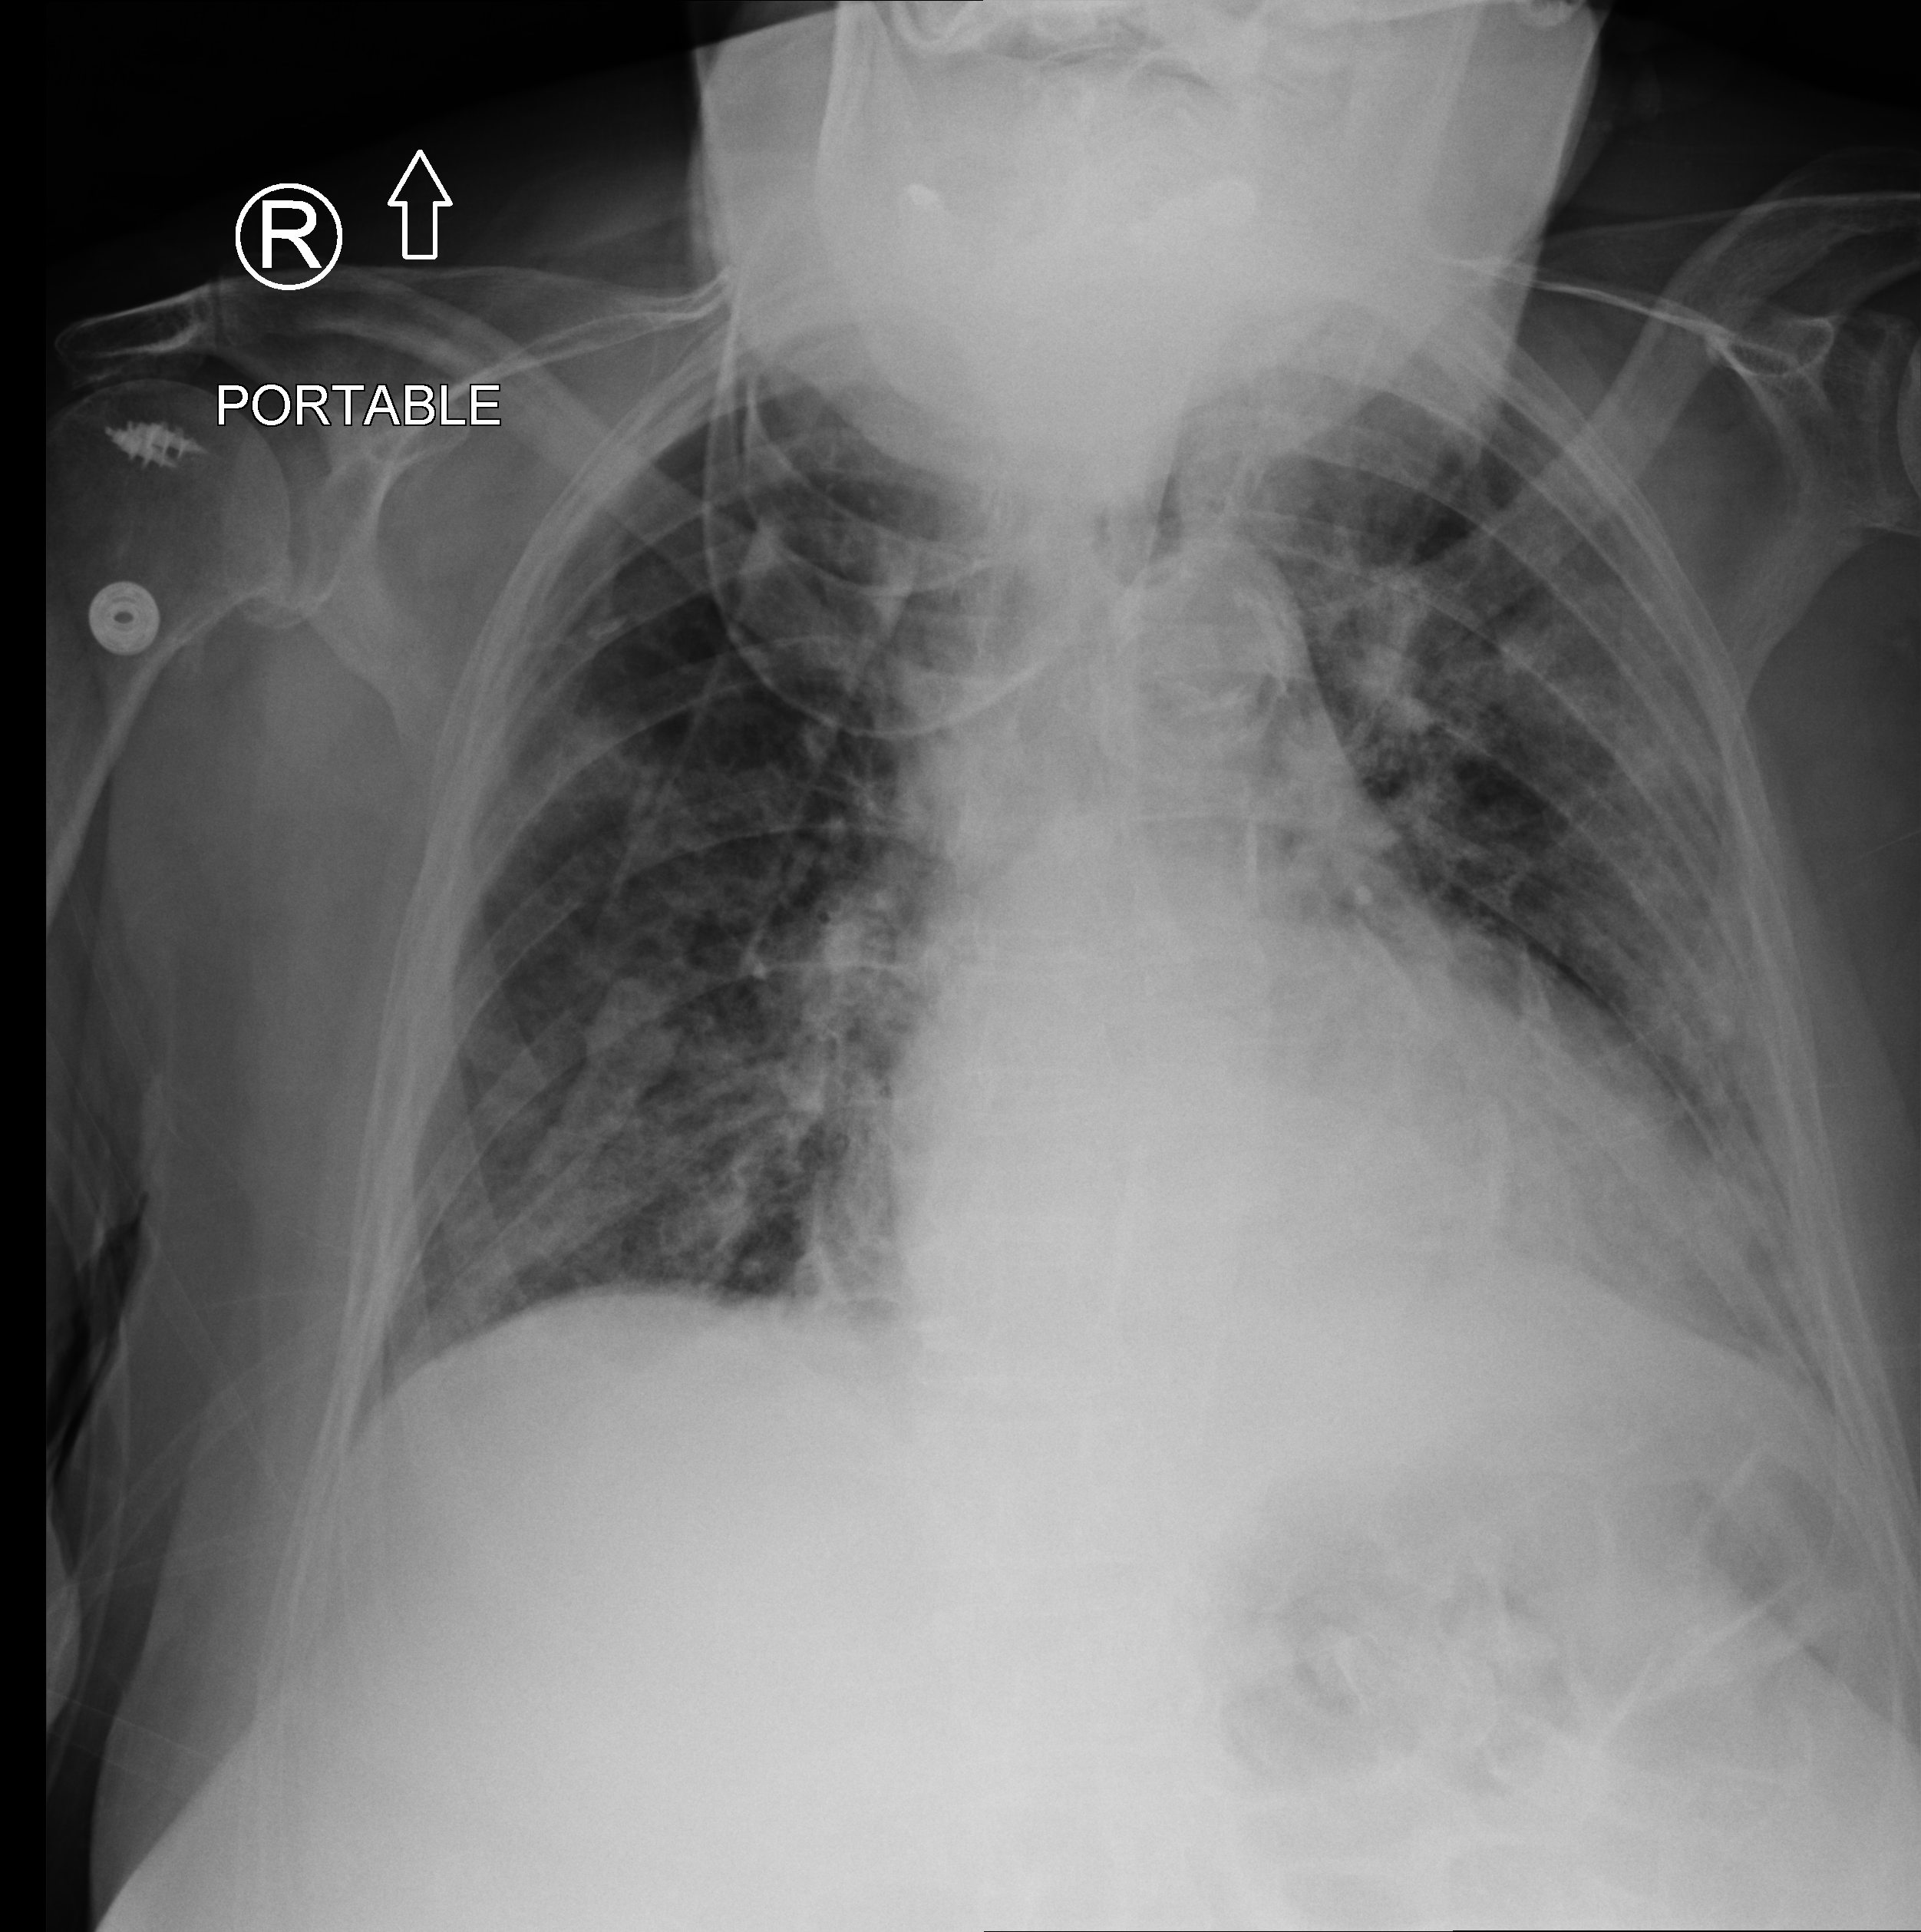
Frontal chest radiograph.
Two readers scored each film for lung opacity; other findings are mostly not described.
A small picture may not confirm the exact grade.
Right lung: ground-glass opacity, involving 25–50%. Left lung: ground-glass opacity, involving 51–75%.